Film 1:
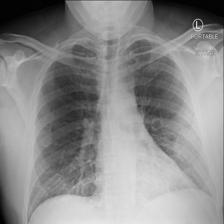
Frontal chest radiograph.
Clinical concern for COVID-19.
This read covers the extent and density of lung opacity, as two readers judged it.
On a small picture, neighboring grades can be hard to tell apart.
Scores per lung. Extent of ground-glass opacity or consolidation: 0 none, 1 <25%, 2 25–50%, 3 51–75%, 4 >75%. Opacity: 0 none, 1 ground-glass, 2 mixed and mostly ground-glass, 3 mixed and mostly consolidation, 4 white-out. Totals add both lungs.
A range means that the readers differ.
Right lung extent 1, opacity 1; left lung extent 1–2, opacity 1. Mean totals: extent 2.5 of 8, opacity 2 of 8.
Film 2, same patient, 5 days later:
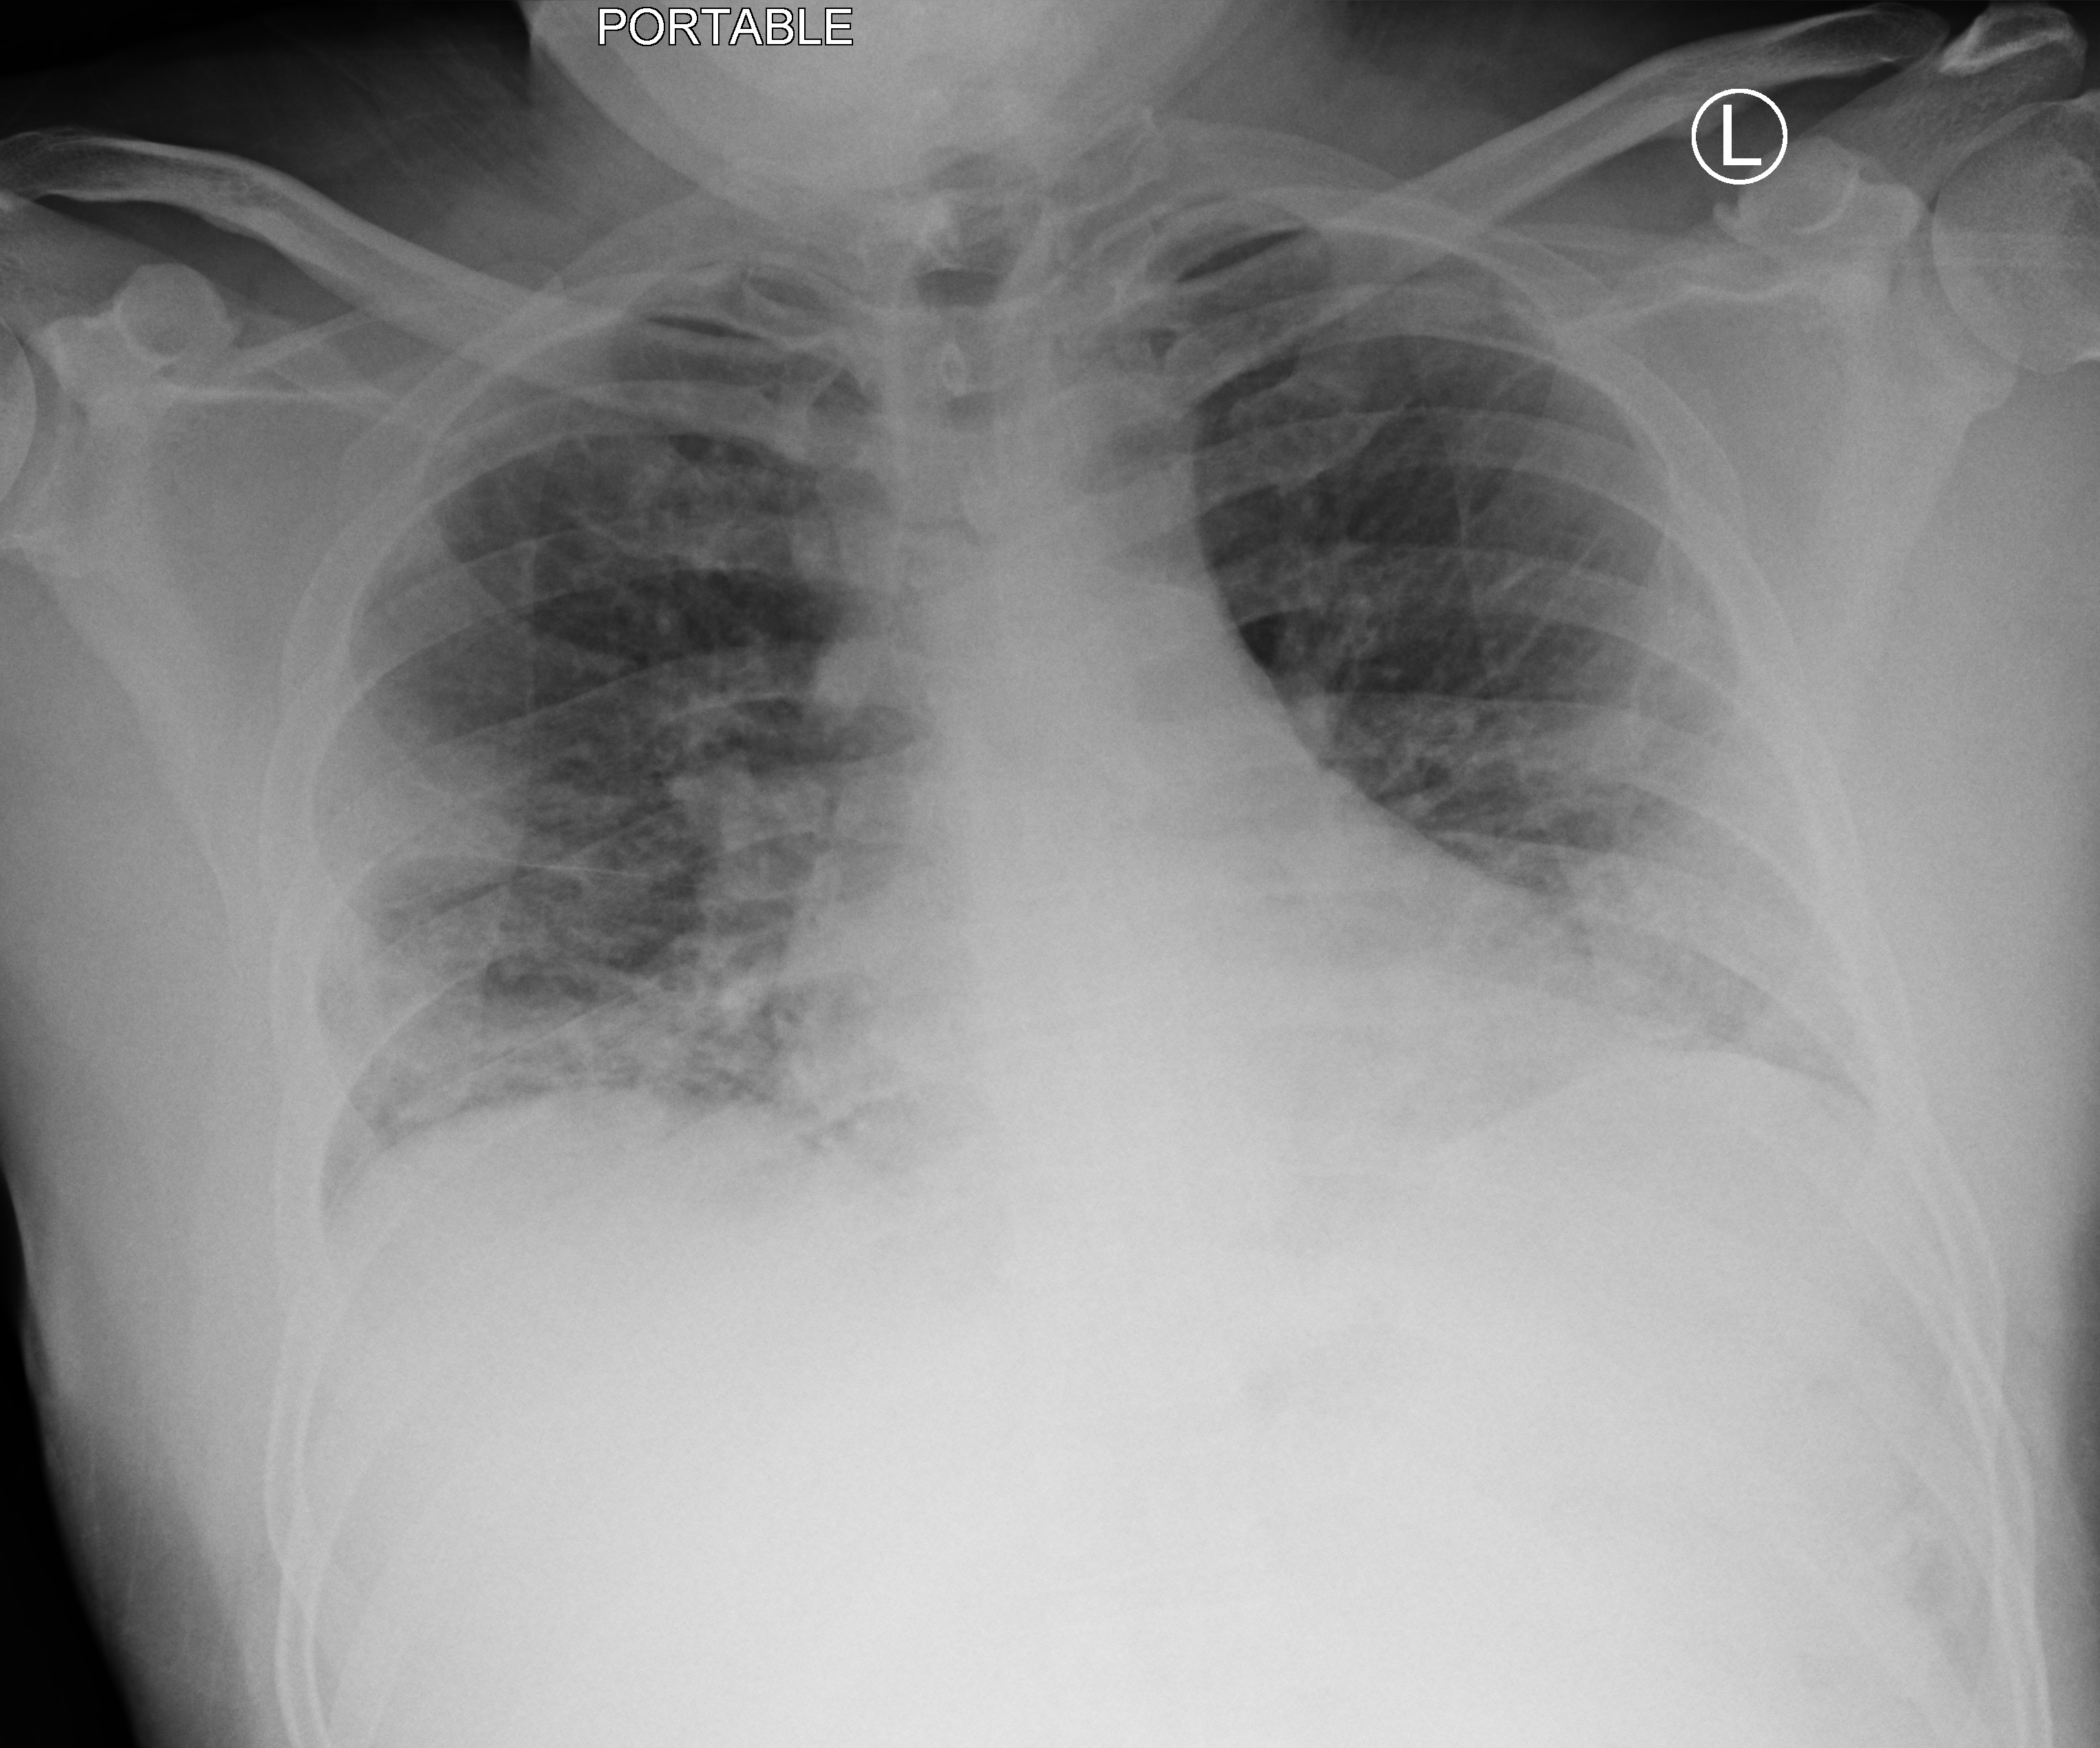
Right lung extent 2, opacity 1; left lung extent 2, opacity 1. Mean totals: extent 4 of 8, opacity 2 of 8.
Mean total extent rose from 2.5 of 8 on the first film to 4 on the last.